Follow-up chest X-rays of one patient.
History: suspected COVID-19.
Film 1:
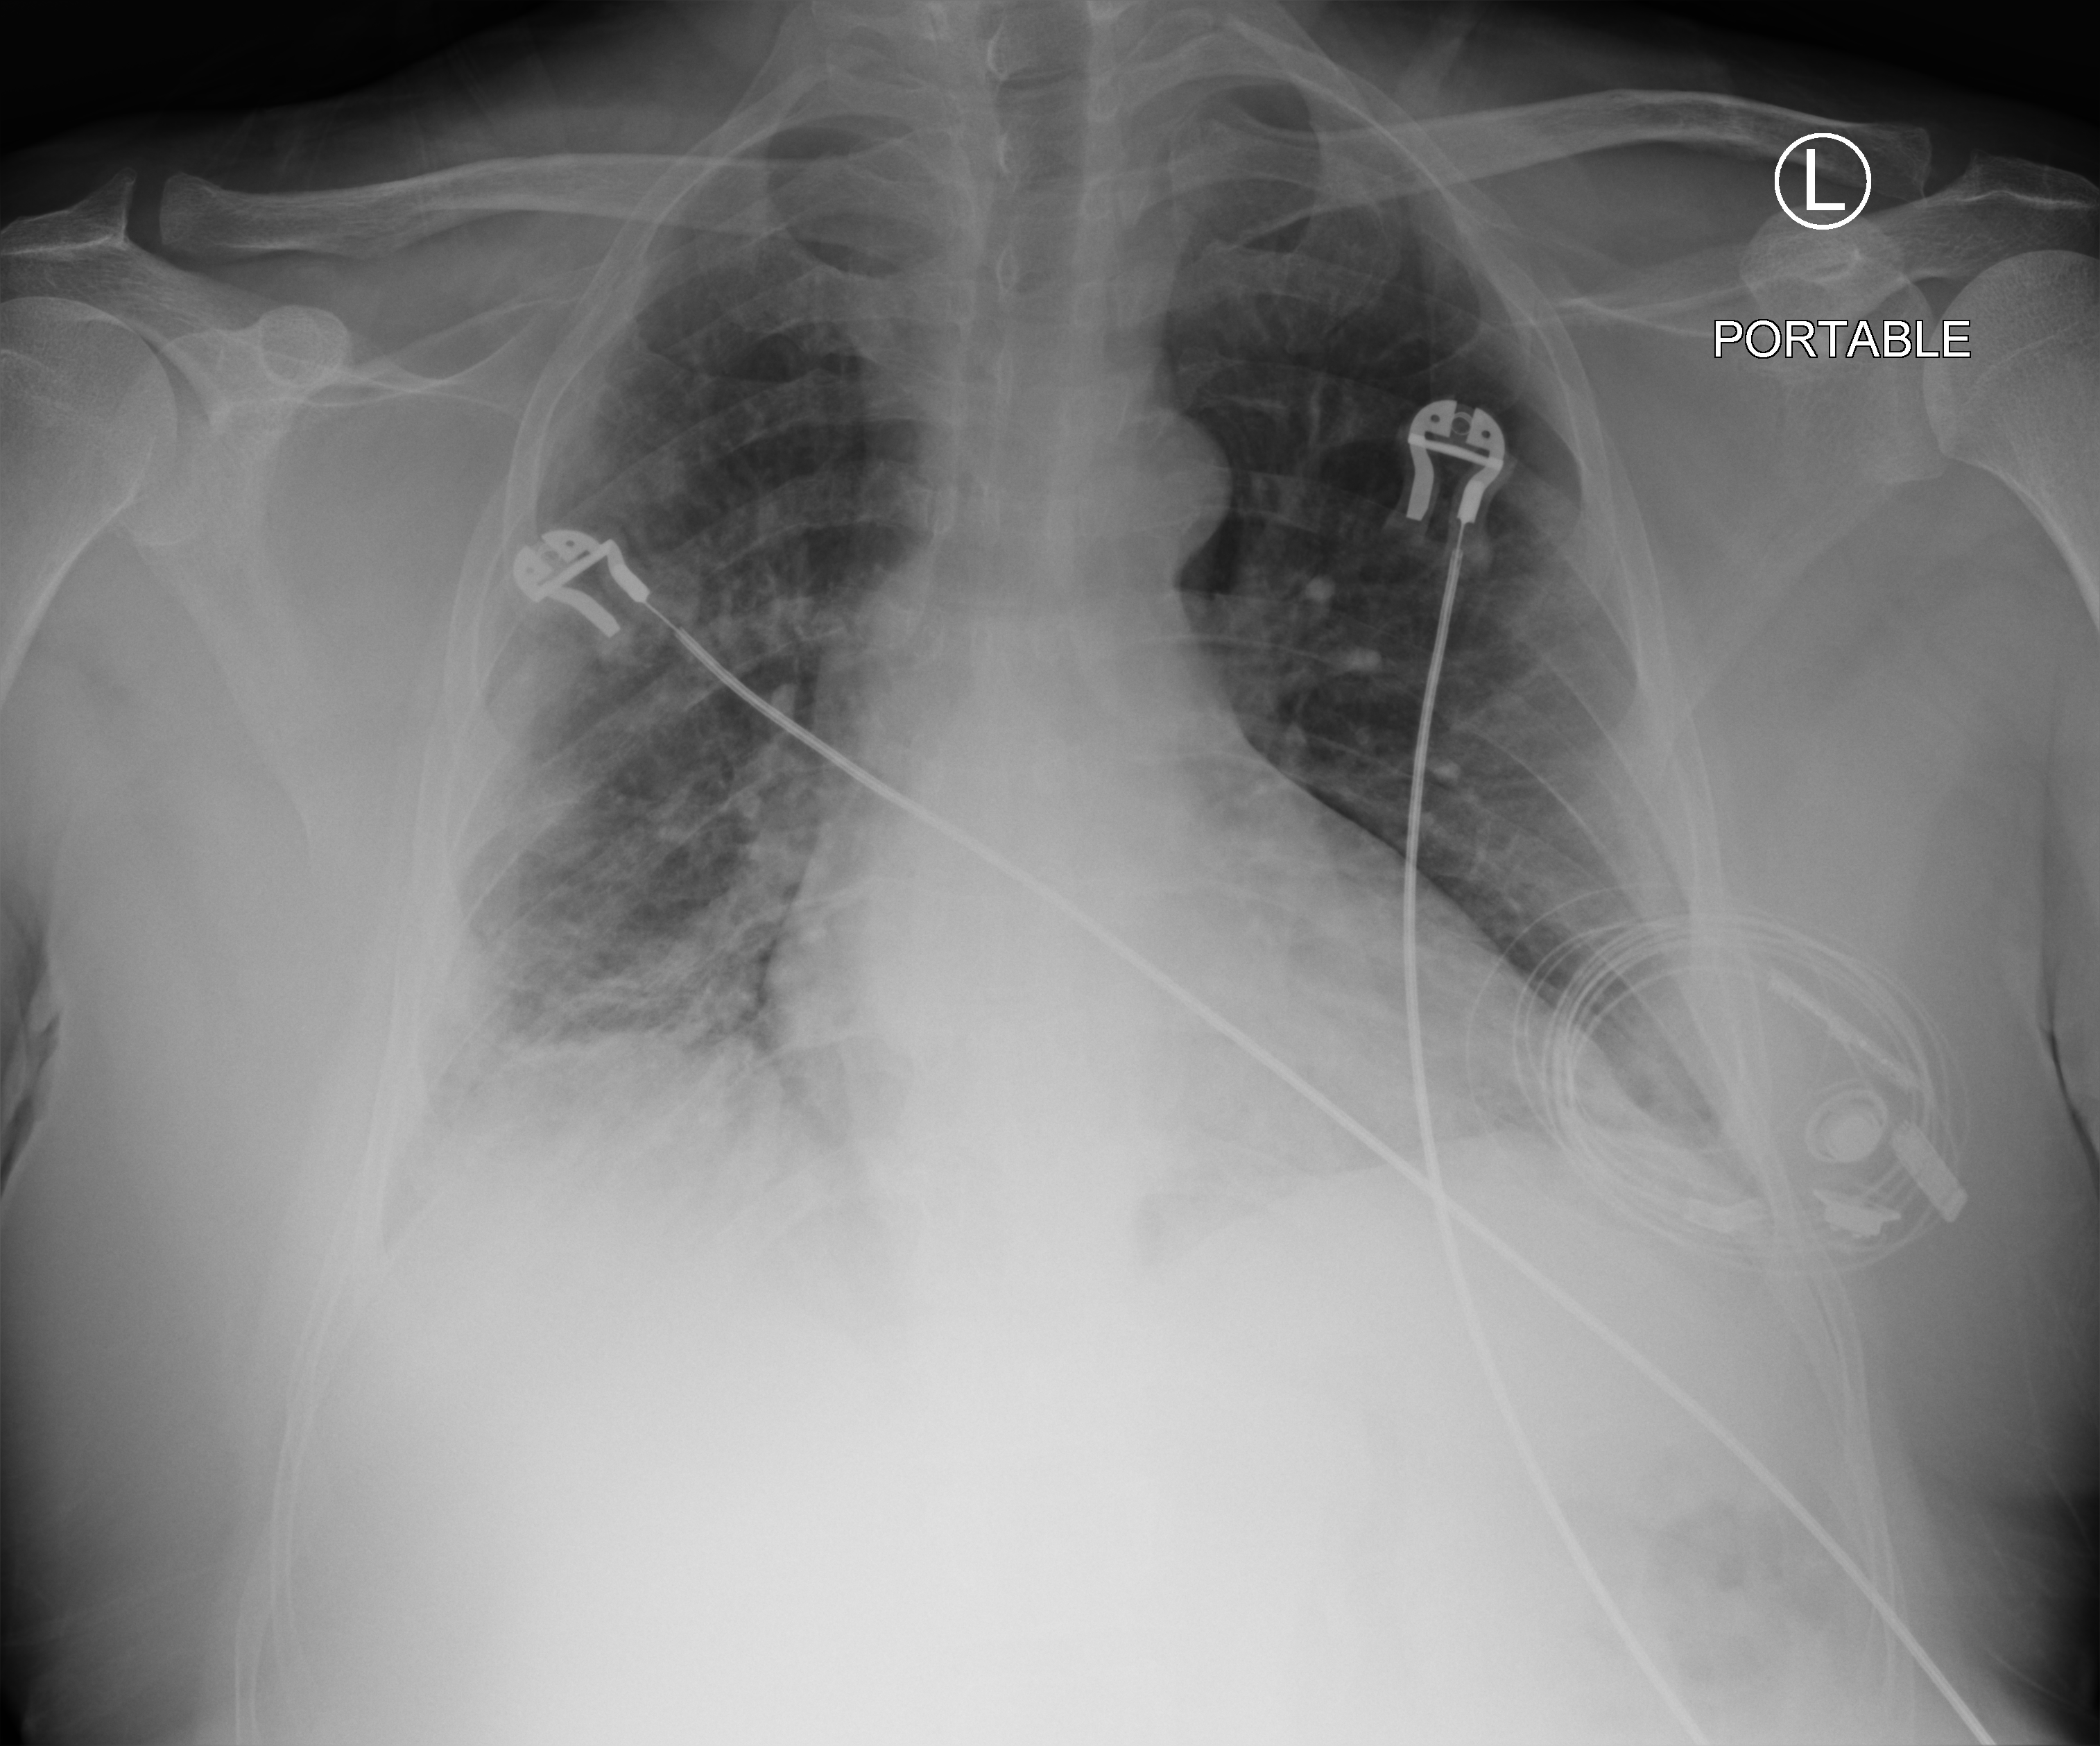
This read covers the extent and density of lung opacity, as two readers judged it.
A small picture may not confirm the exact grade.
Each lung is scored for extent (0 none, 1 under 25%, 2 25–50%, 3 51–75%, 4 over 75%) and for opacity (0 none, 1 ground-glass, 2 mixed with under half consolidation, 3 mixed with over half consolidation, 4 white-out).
Reader 1: extent right 3, left 2 (total 5); opacity right 2, left 1 (total 3).
Reader 2: extent right 3, left 3 (total 6); opacity right 2, left 2 (total 4).
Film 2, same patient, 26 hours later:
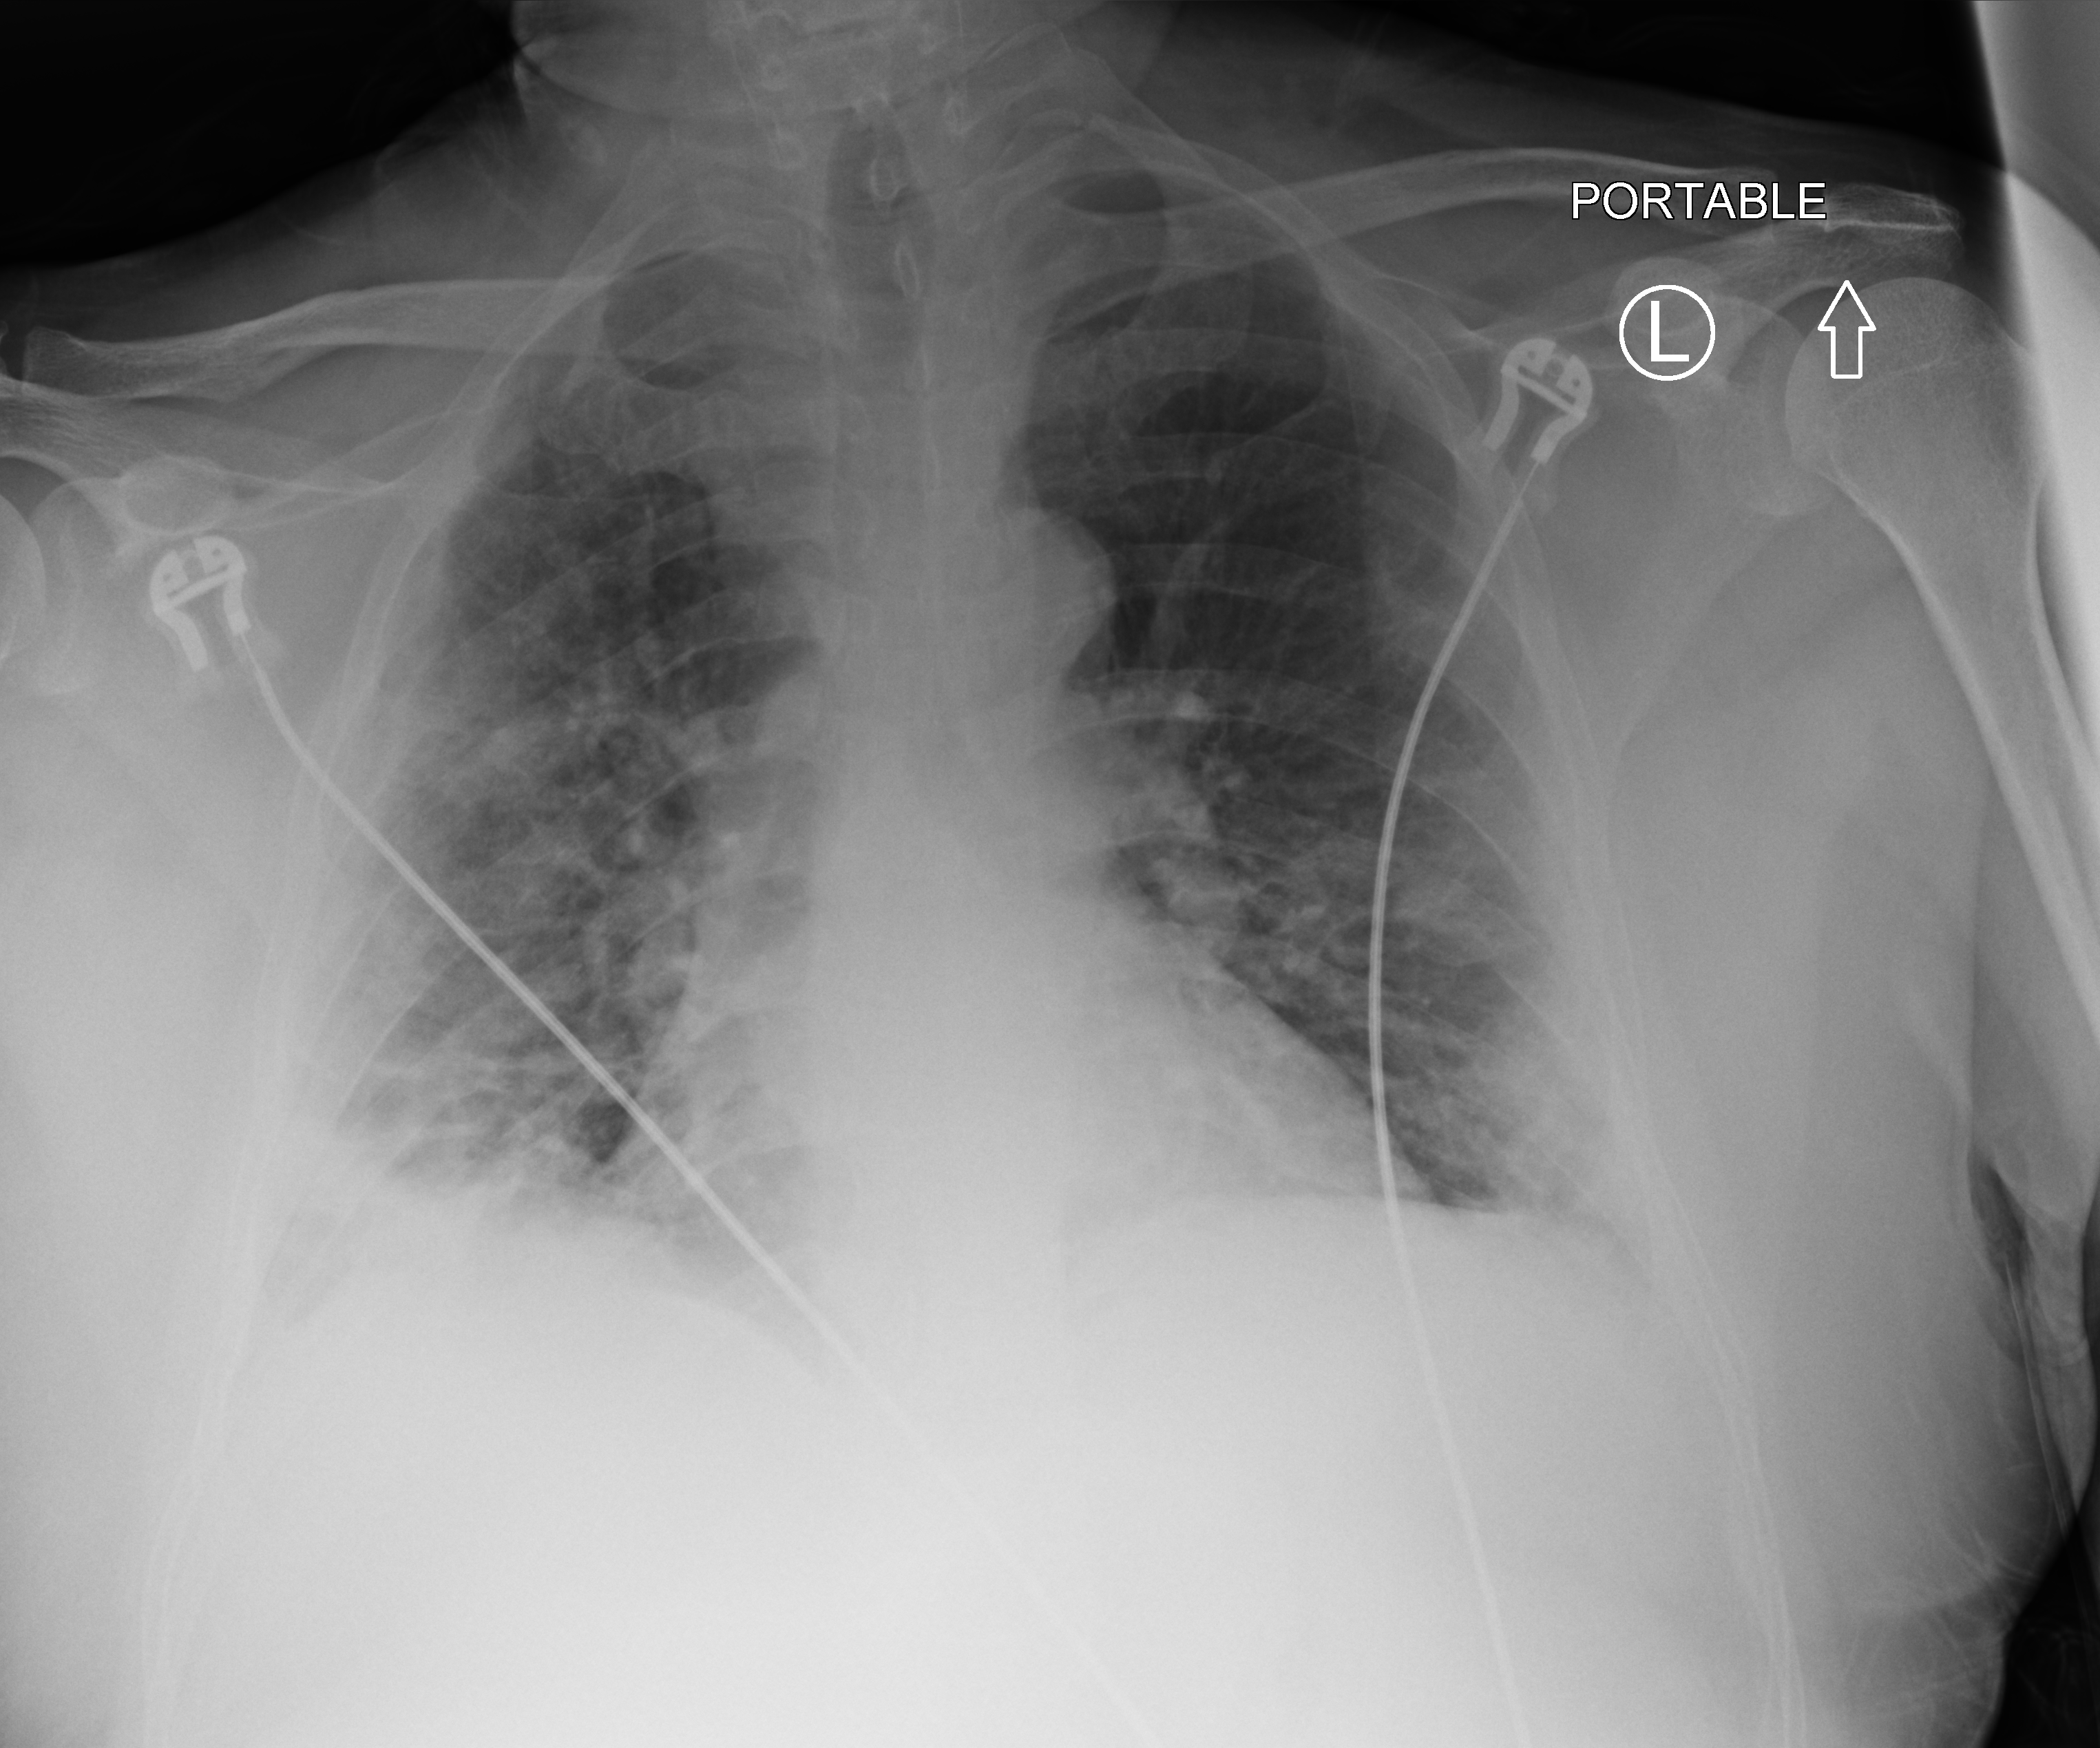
Reader 1: extent right 3, left 1 (total 4); opacity right 2, left 1 (total 3).
Reader 2: extent right 3, left 3 (total 6); opacity right 2, left 2 (total 4).
Mean total extent fell from 5.5 of 8 on the first film to 5 on the last.